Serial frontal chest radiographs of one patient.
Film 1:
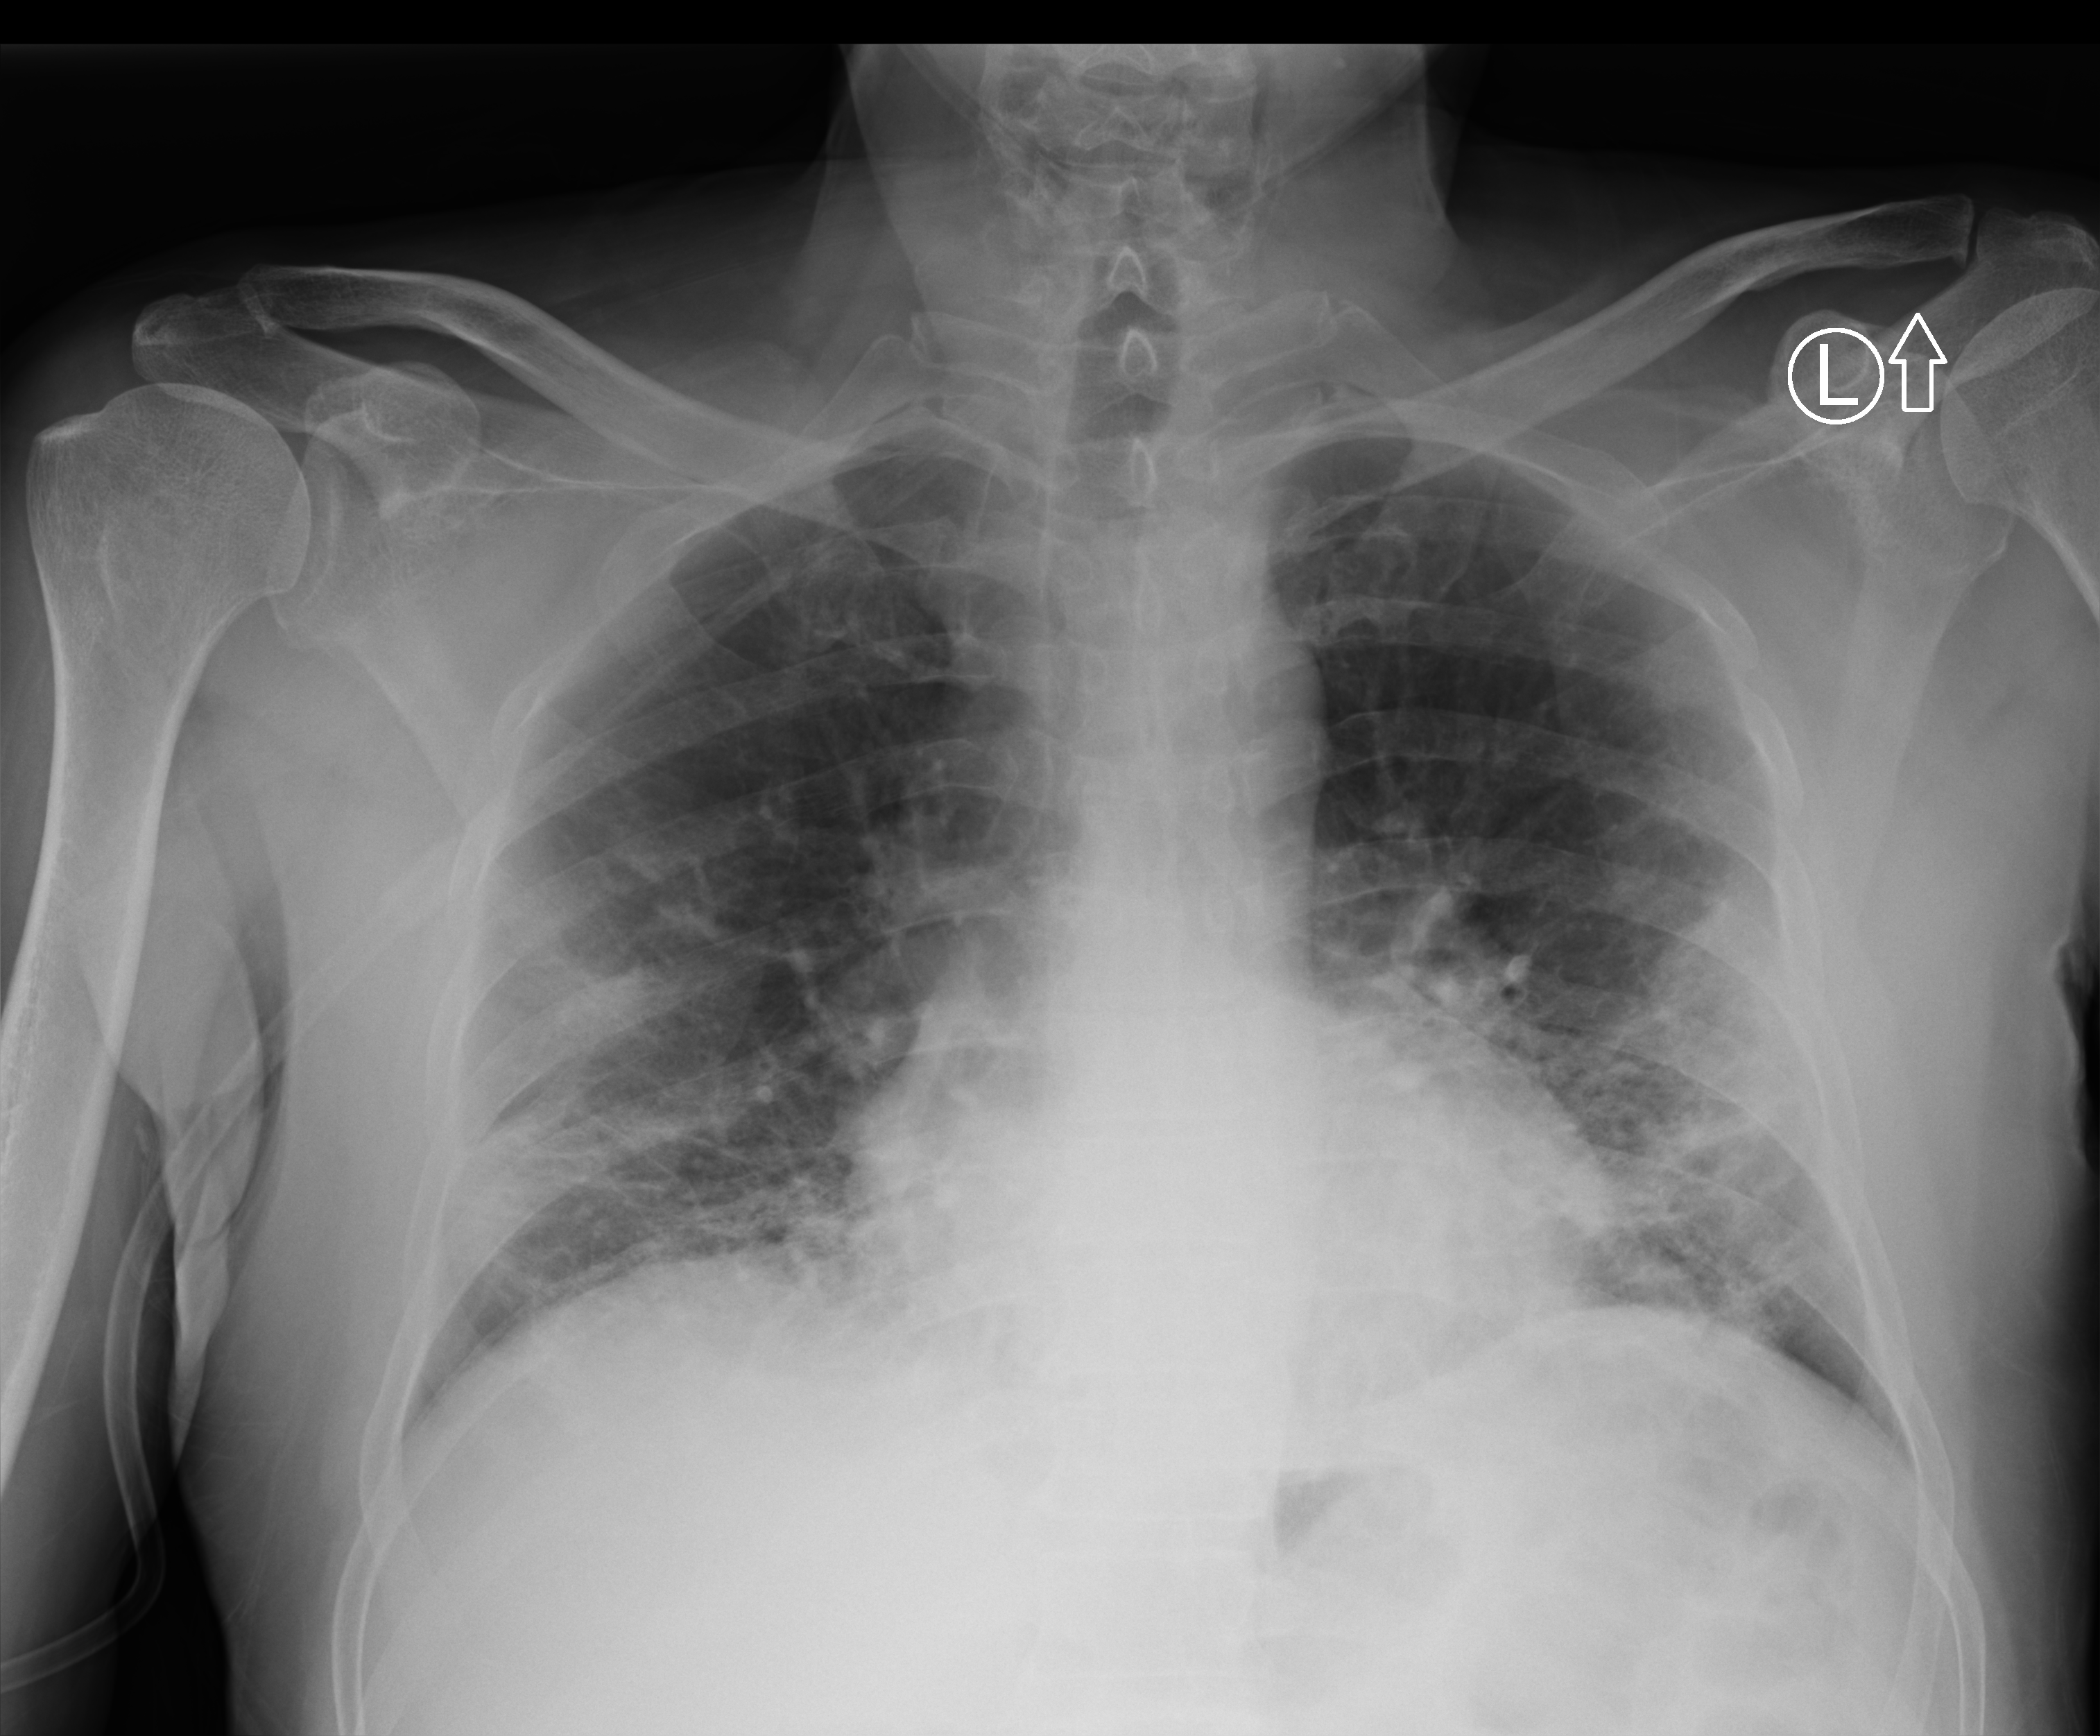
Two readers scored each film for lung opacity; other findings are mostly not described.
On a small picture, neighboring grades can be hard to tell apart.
Right lung: mixed opacity, mostly ground-glass, involving 25–50%. Left lung: mixed opacity, mostly ground-glass, involving 25–50%.
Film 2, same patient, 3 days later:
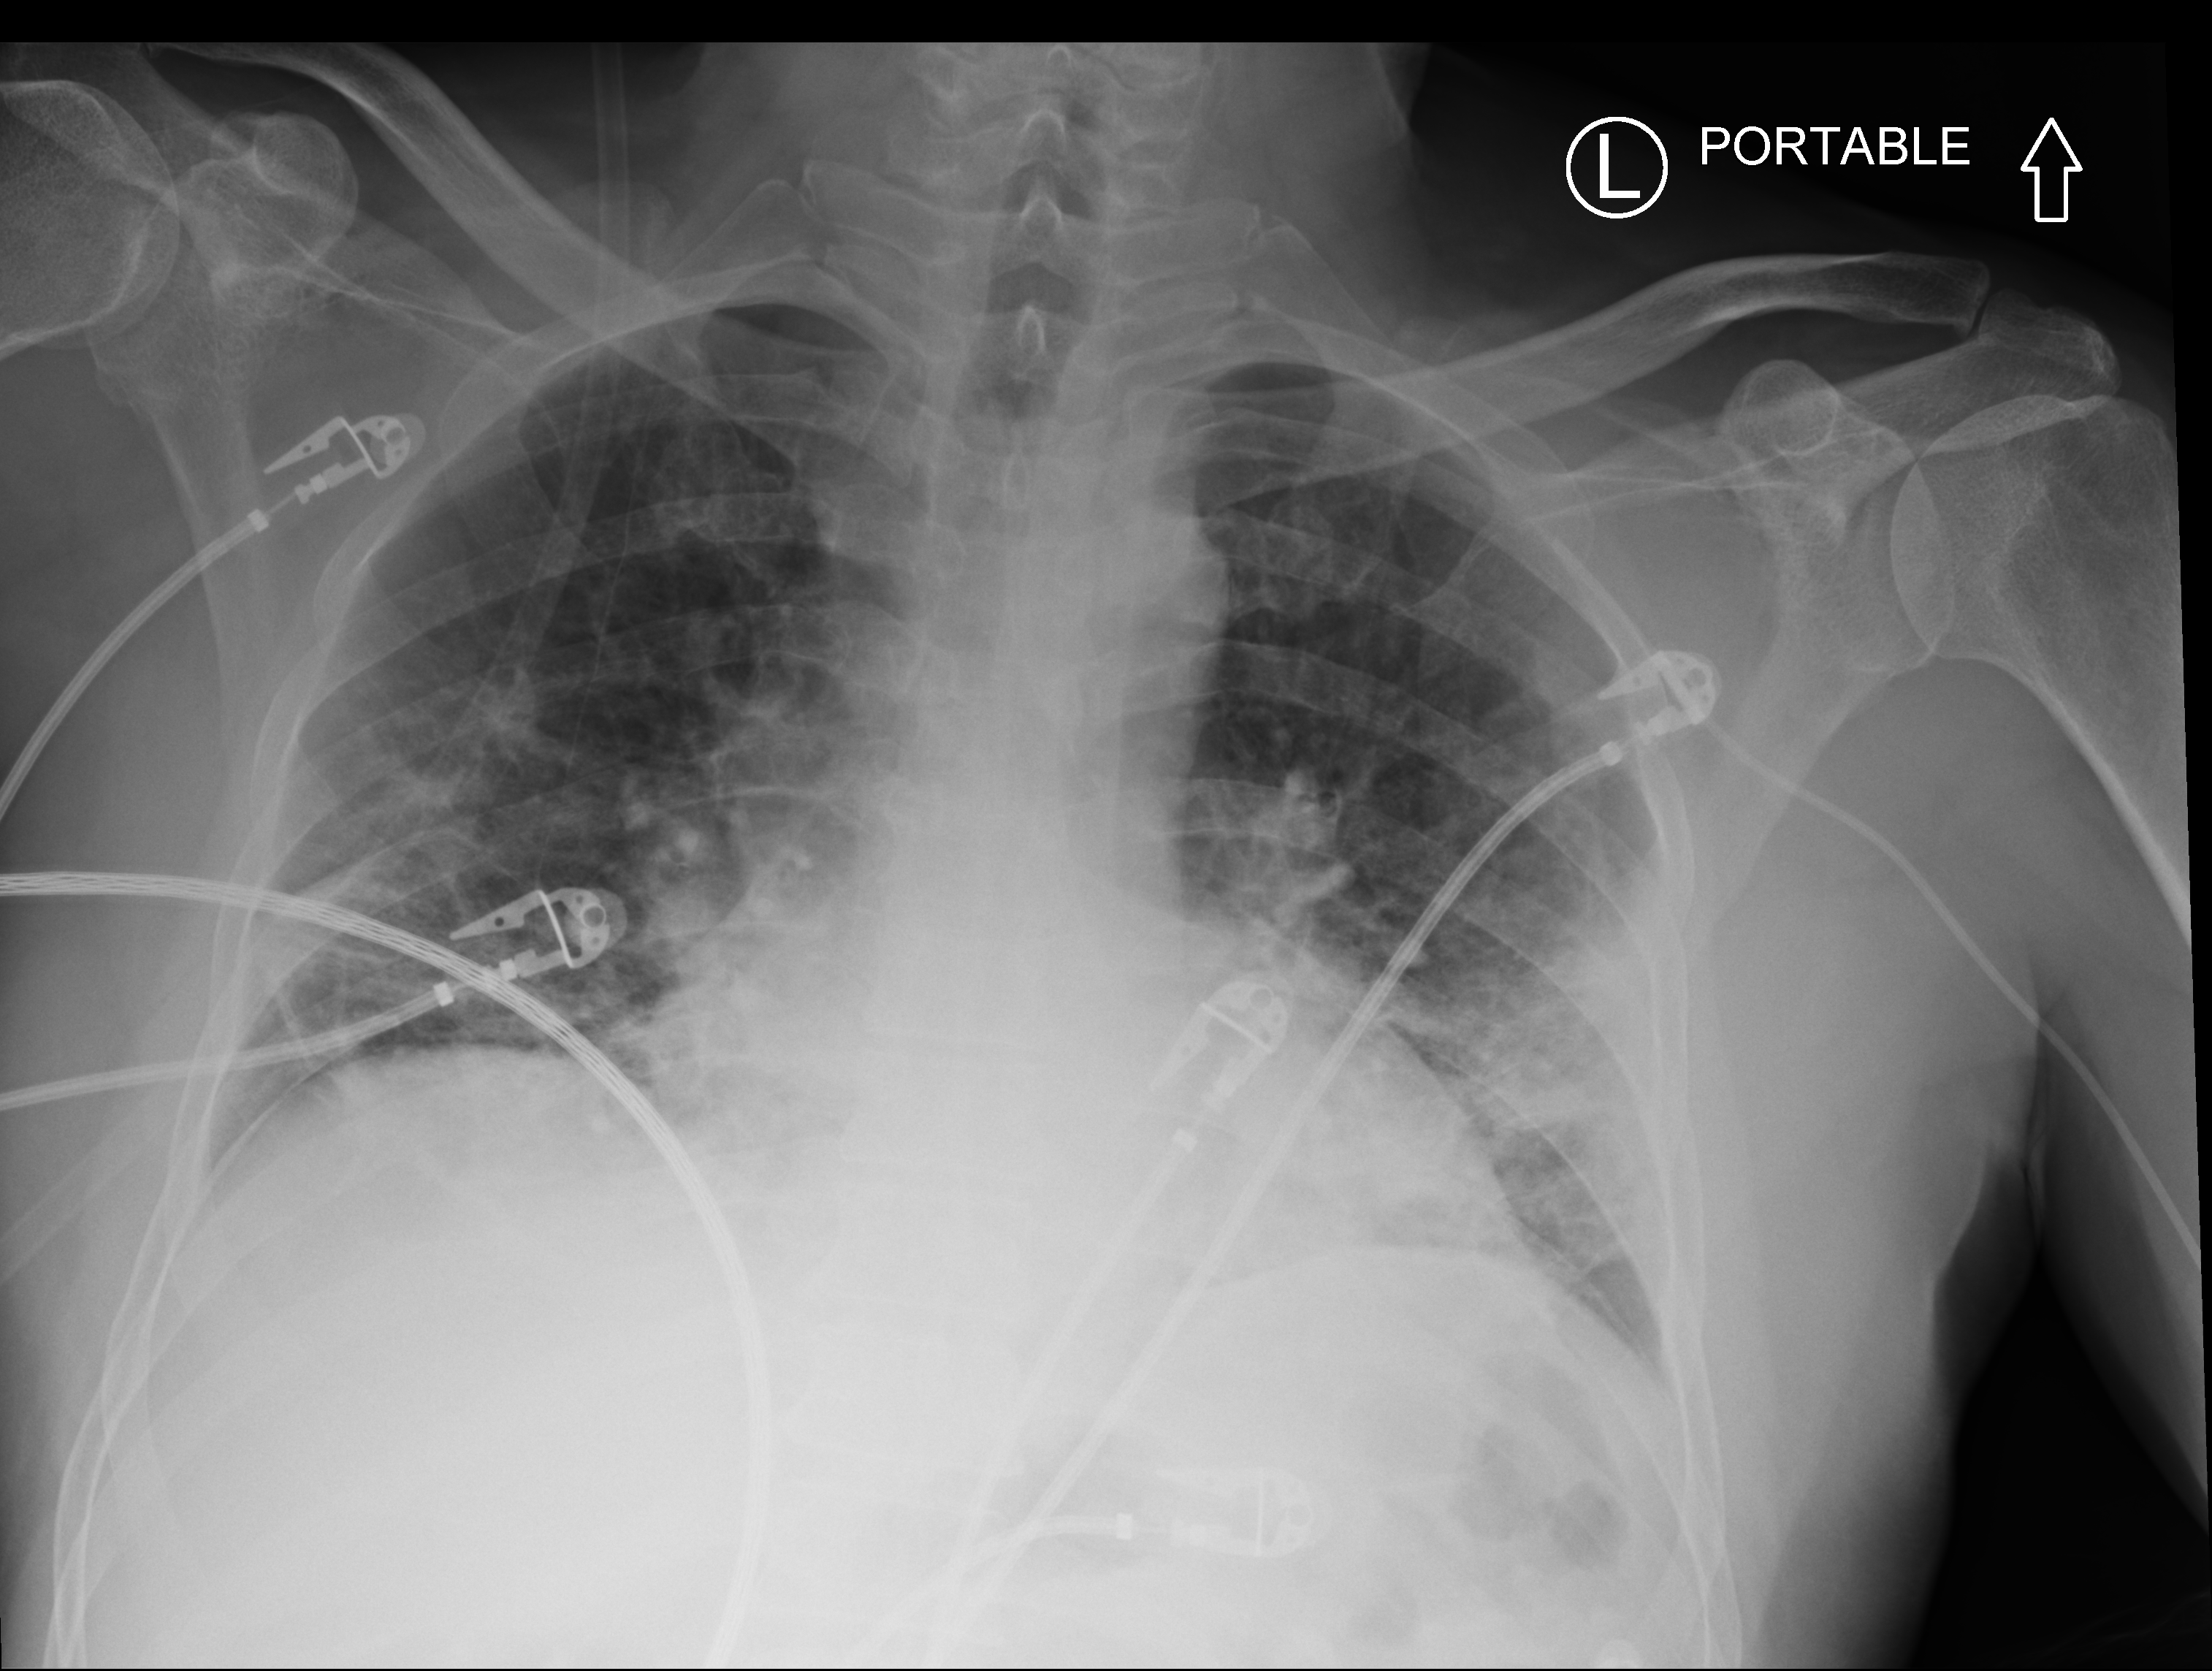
Right lung: mixed opacity, mostly ground-glass, involving 25–50%. Left lung: mixed opacity, mostly ground-glass, involving 25–50%.
The first and last films have the same mean total extent, 4 of 8.